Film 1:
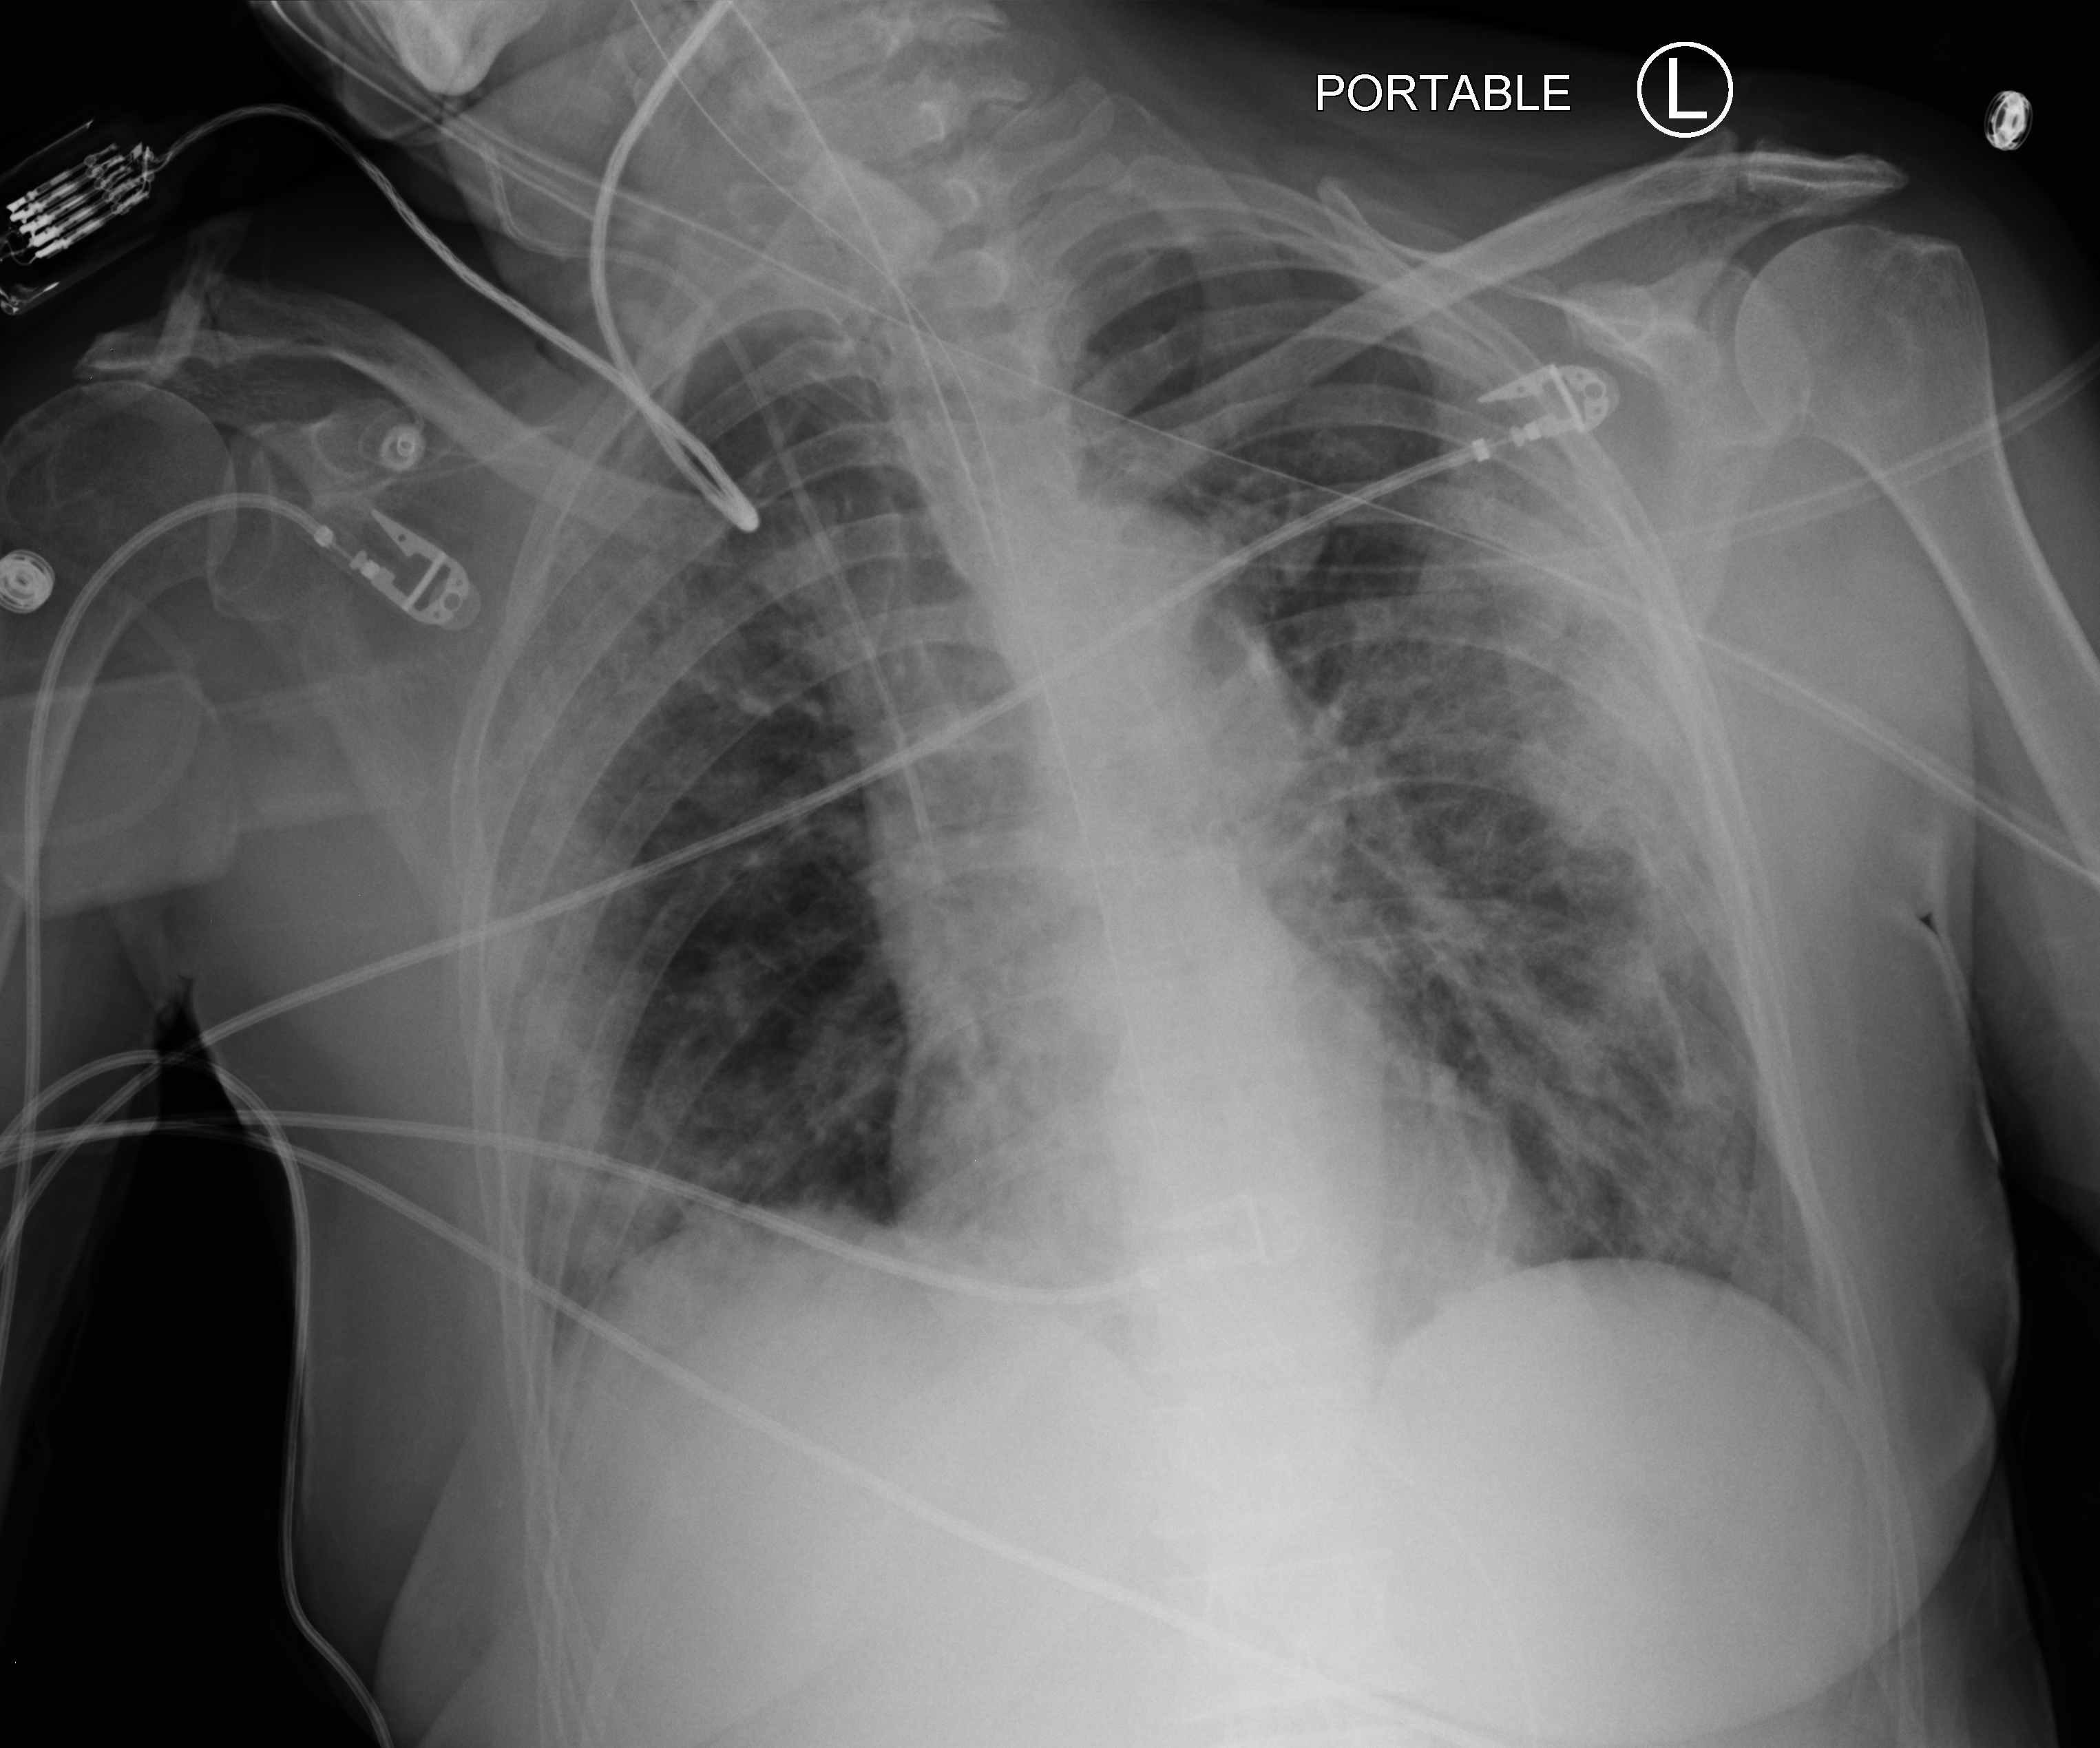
Chest X-ray, frontal view.
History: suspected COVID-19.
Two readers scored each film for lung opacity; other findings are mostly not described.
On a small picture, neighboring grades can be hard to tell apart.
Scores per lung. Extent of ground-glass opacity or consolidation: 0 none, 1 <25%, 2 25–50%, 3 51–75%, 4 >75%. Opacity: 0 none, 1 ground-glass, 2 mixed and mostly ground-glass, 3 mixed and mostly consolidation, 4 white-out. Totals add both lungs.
Reader 1: extent right 3, left 3 (total 6); opacity right 2, left 1 (total 3).
Reader 2: extent right 3, left 3 (total 6); opacity right 1, left 3 (total 4).
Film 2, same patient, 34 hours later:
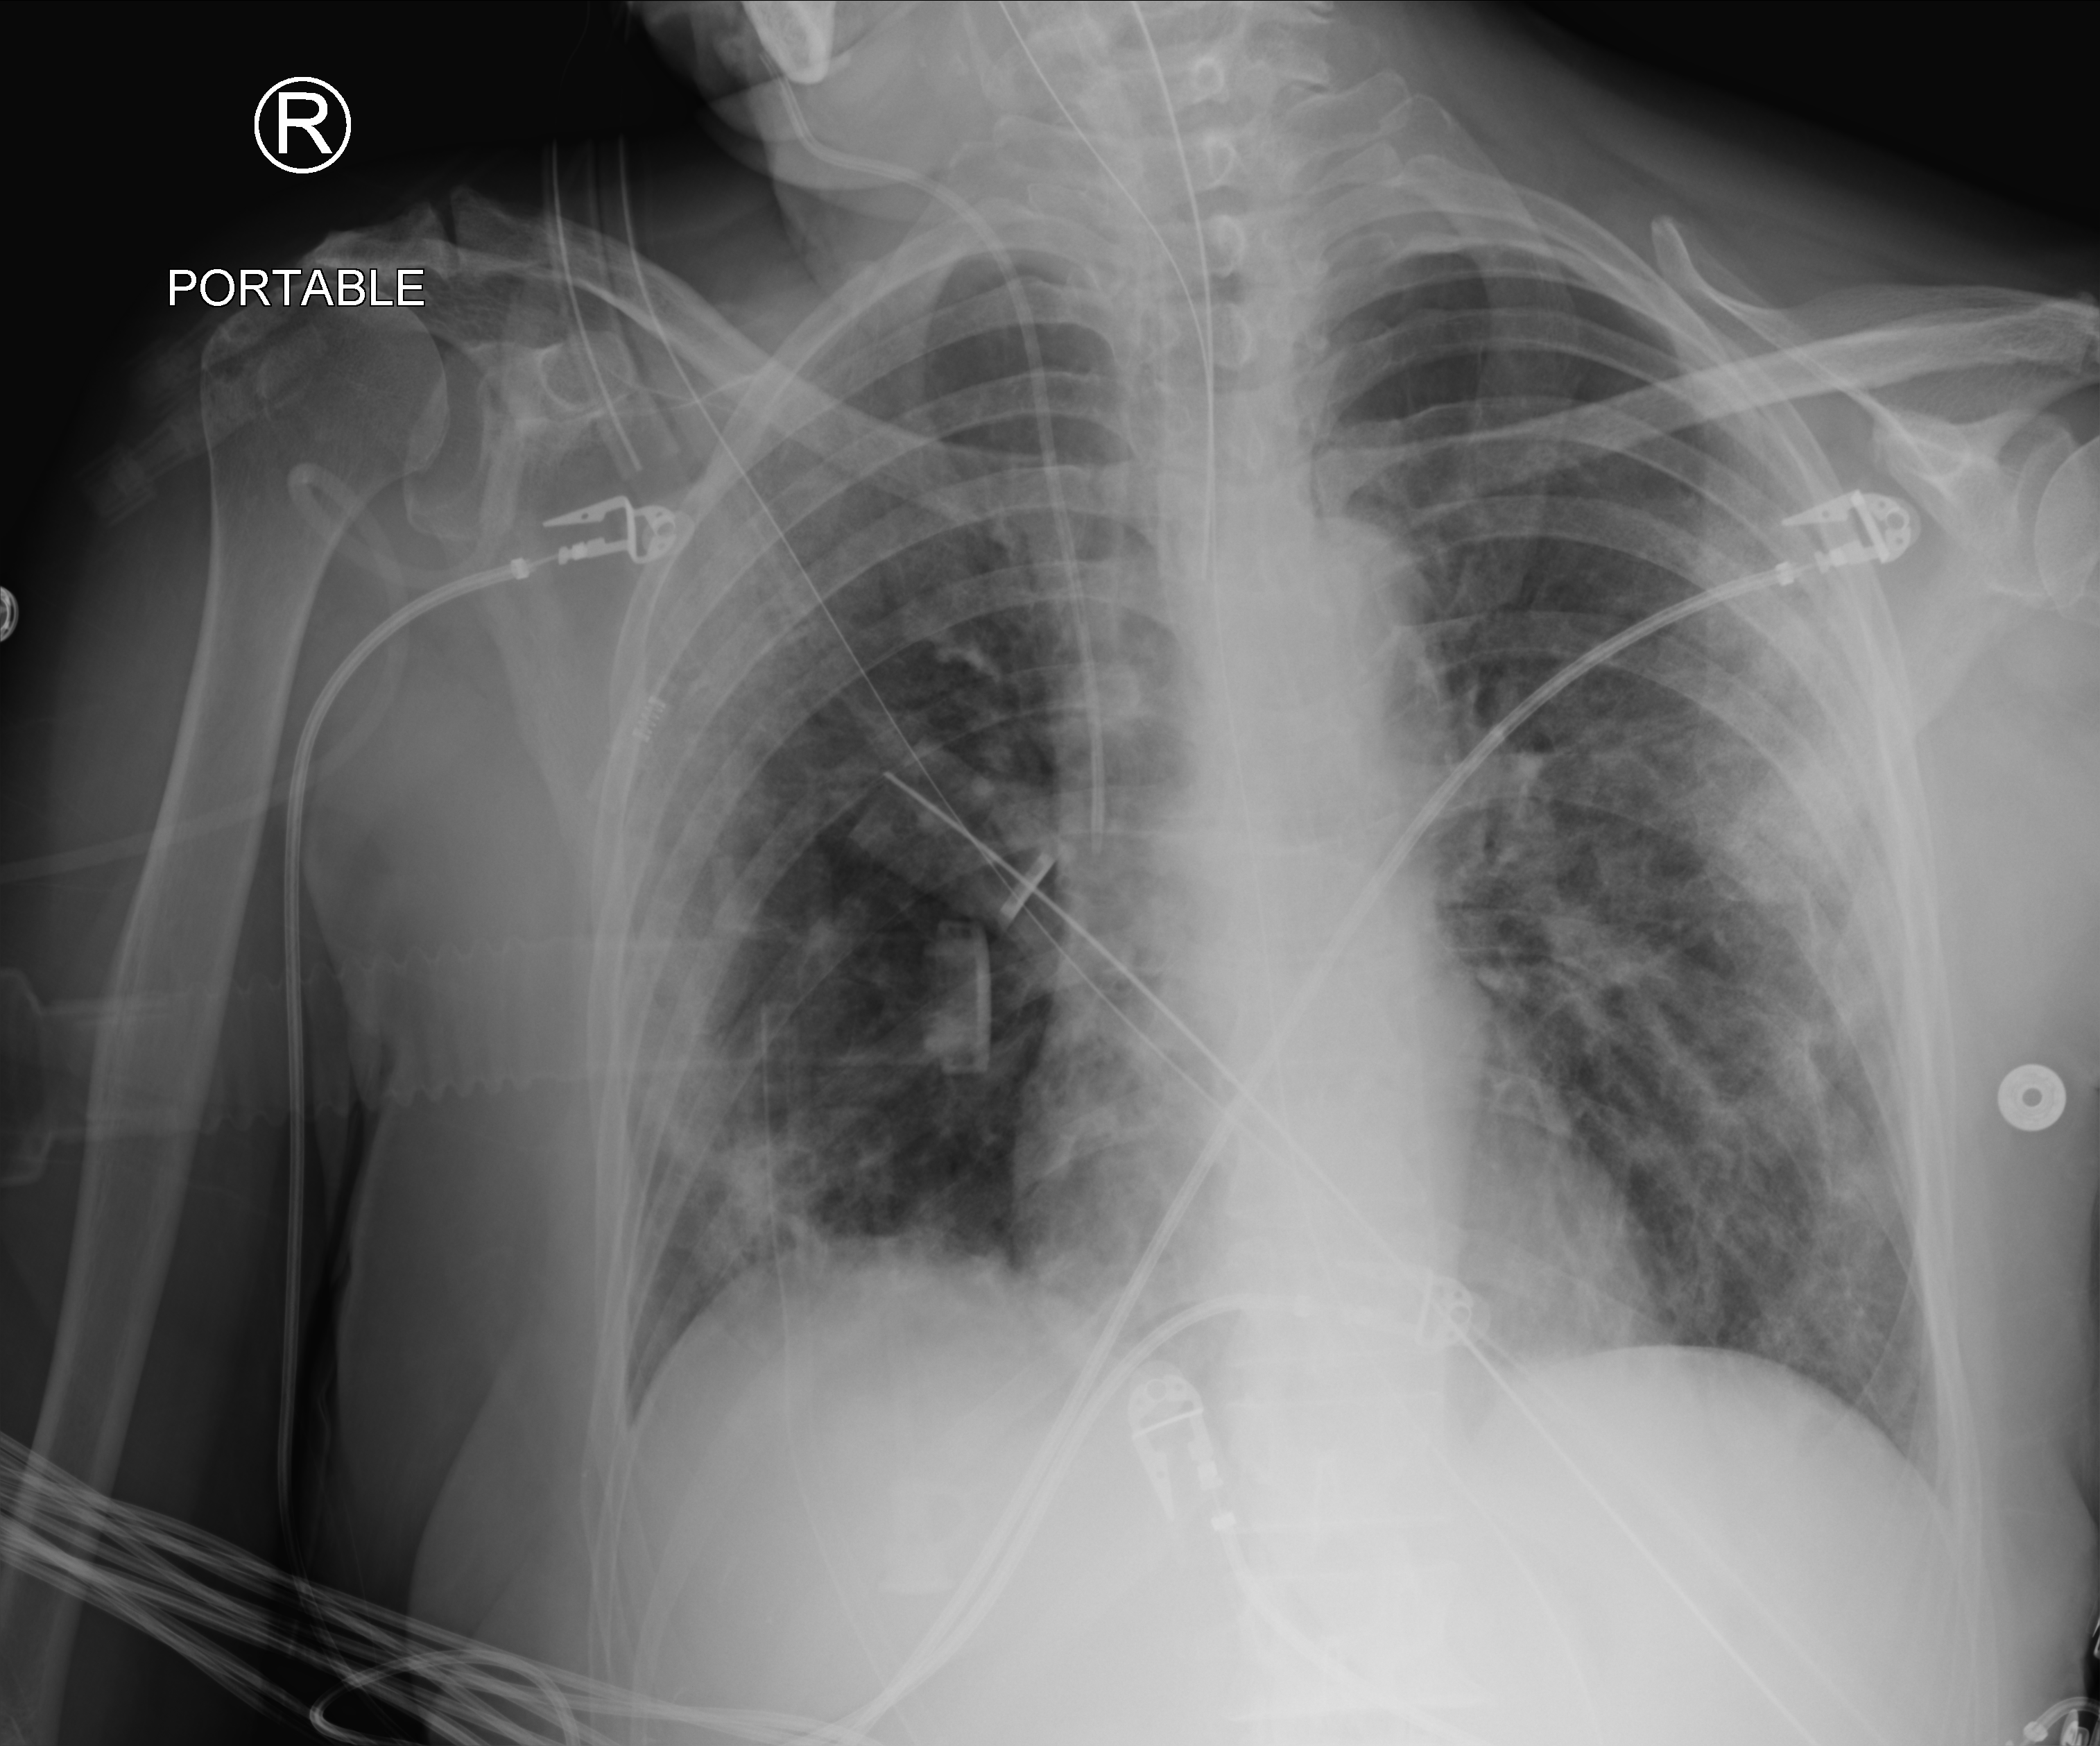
Reader 1: extent right 3, left 3 (total 6); opacity right 2, left 1 (total 3).
Reader 2: extent right 3, left 3 (total 6); opacity right 2, left 2 (total 4).
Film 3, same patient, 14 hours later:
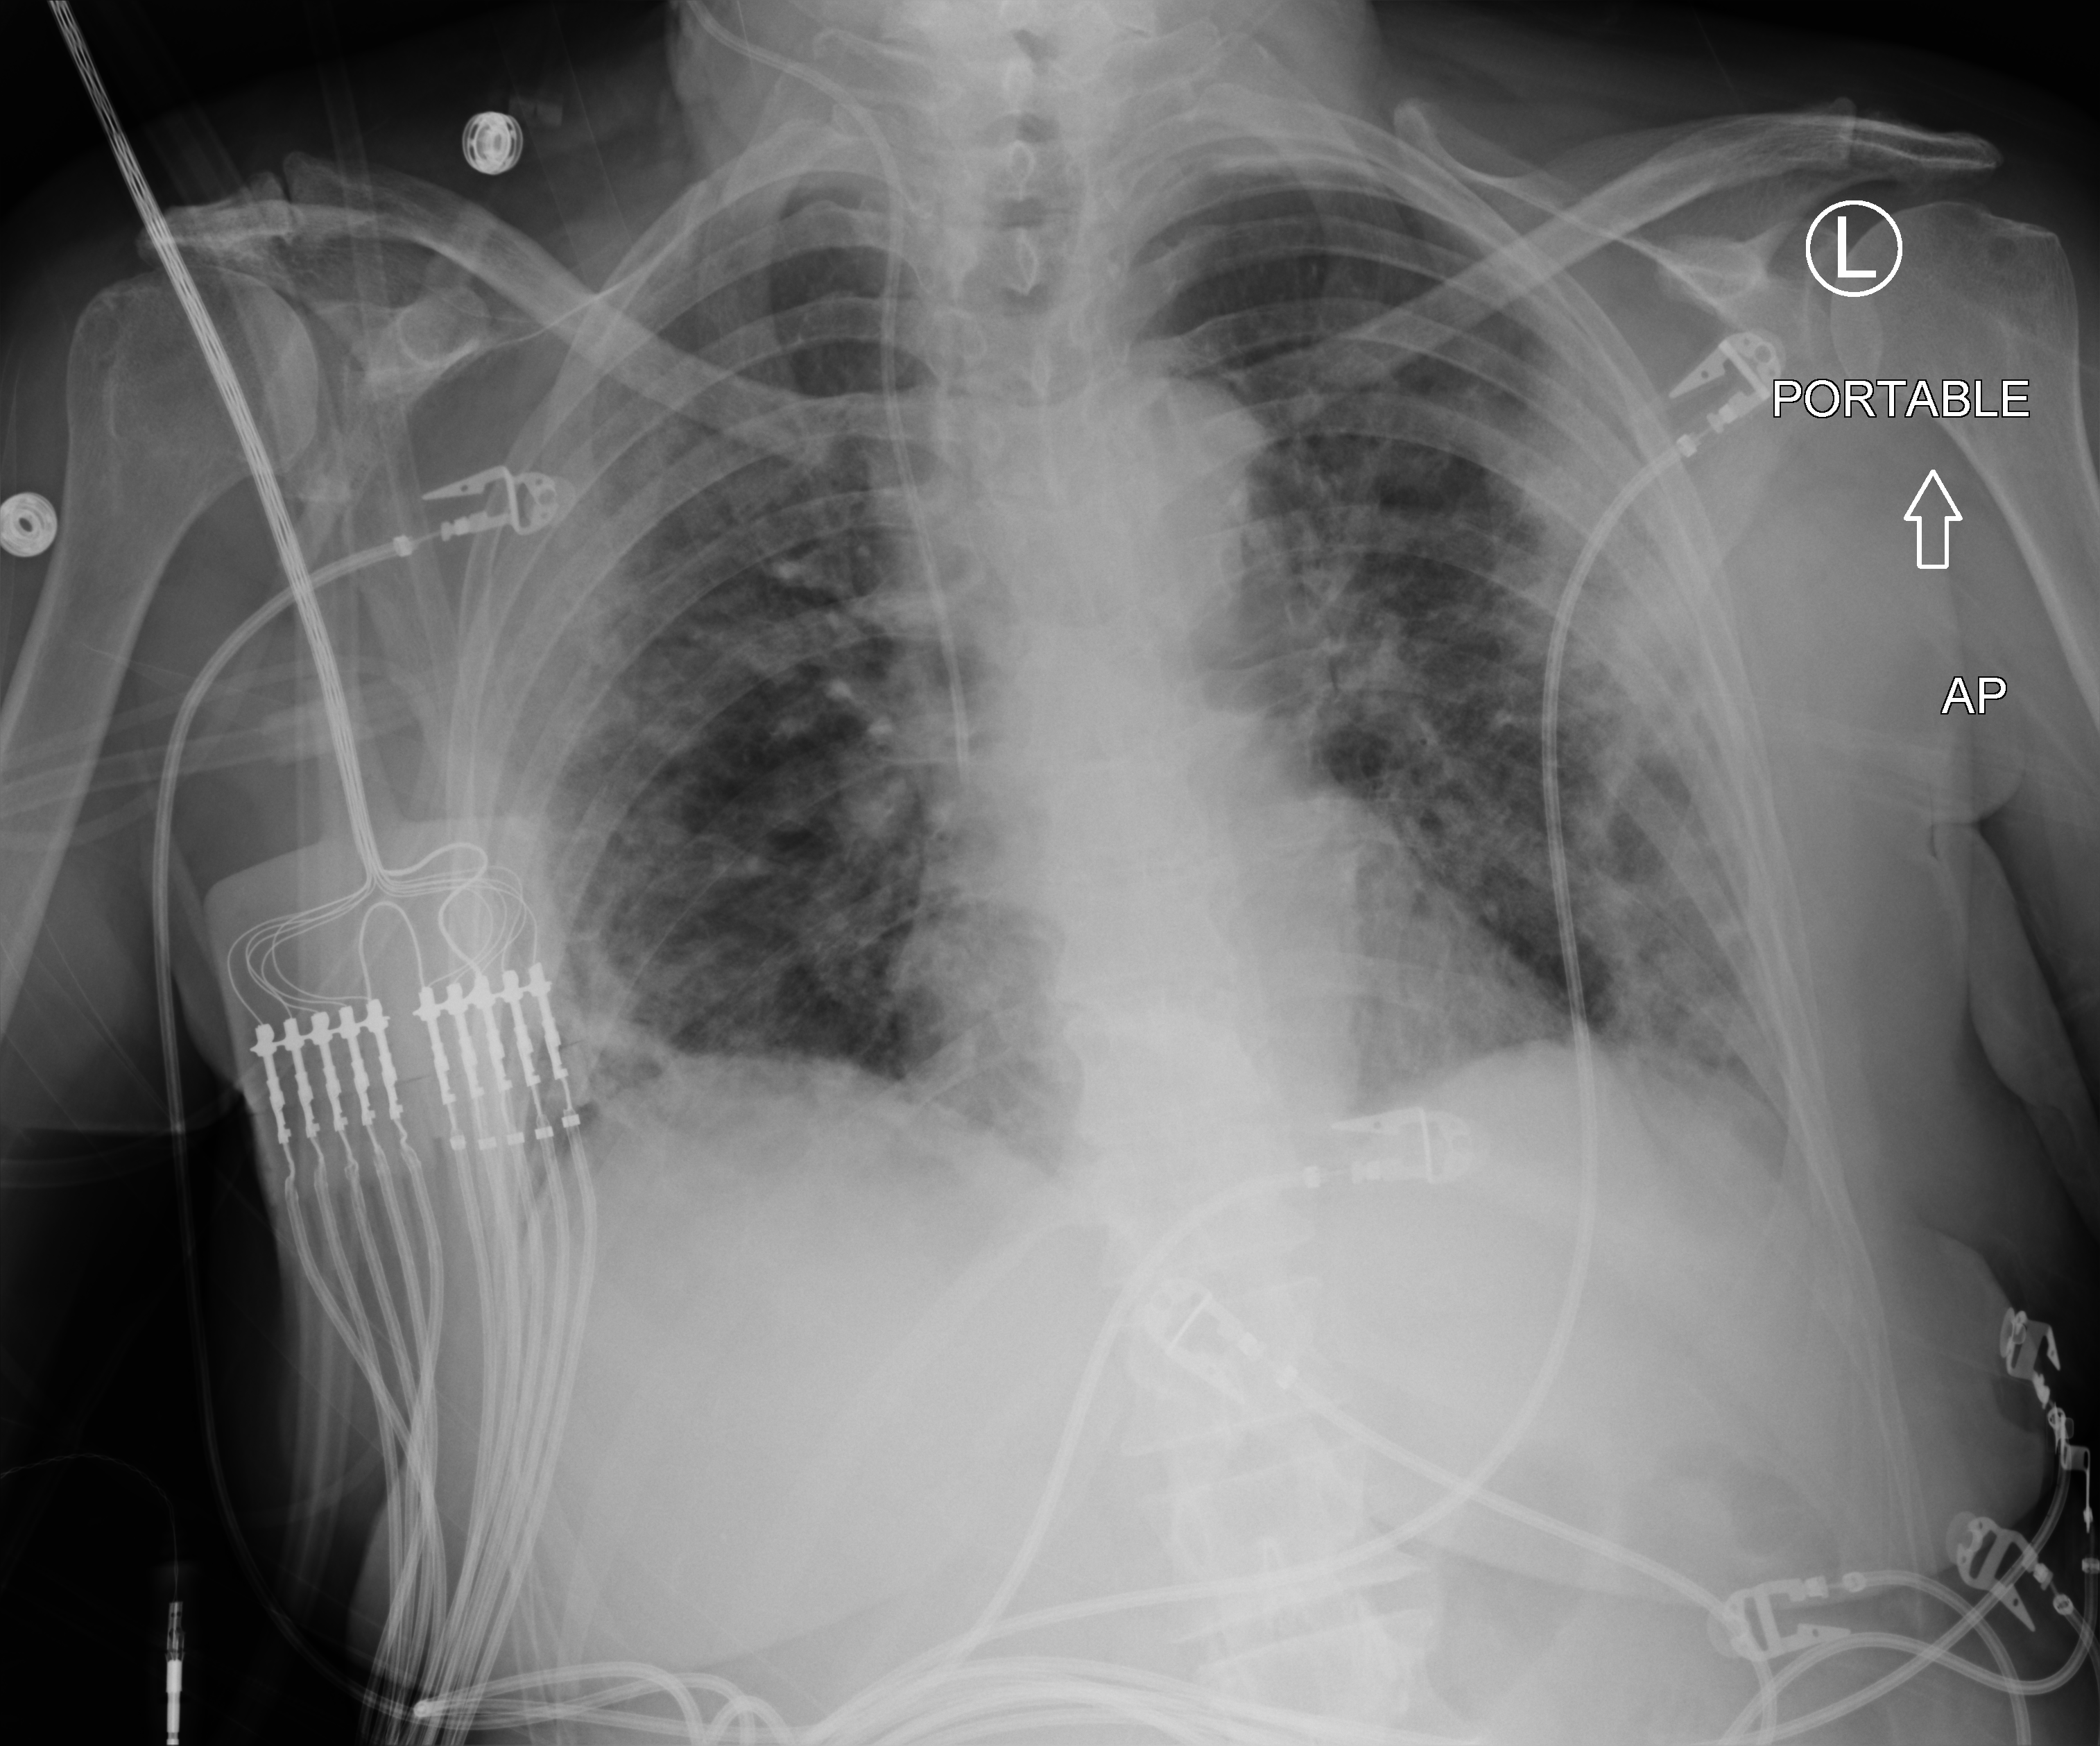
Reader 1: extent right 3, left 3 (total 6); opacity right 1, left 1 (total 2).
Reader 2: extent right 3, left 3 (total 6); opacity right 2, left 2 (total 4).
Mean total extent is 6 of 8 on both the first and the last film.